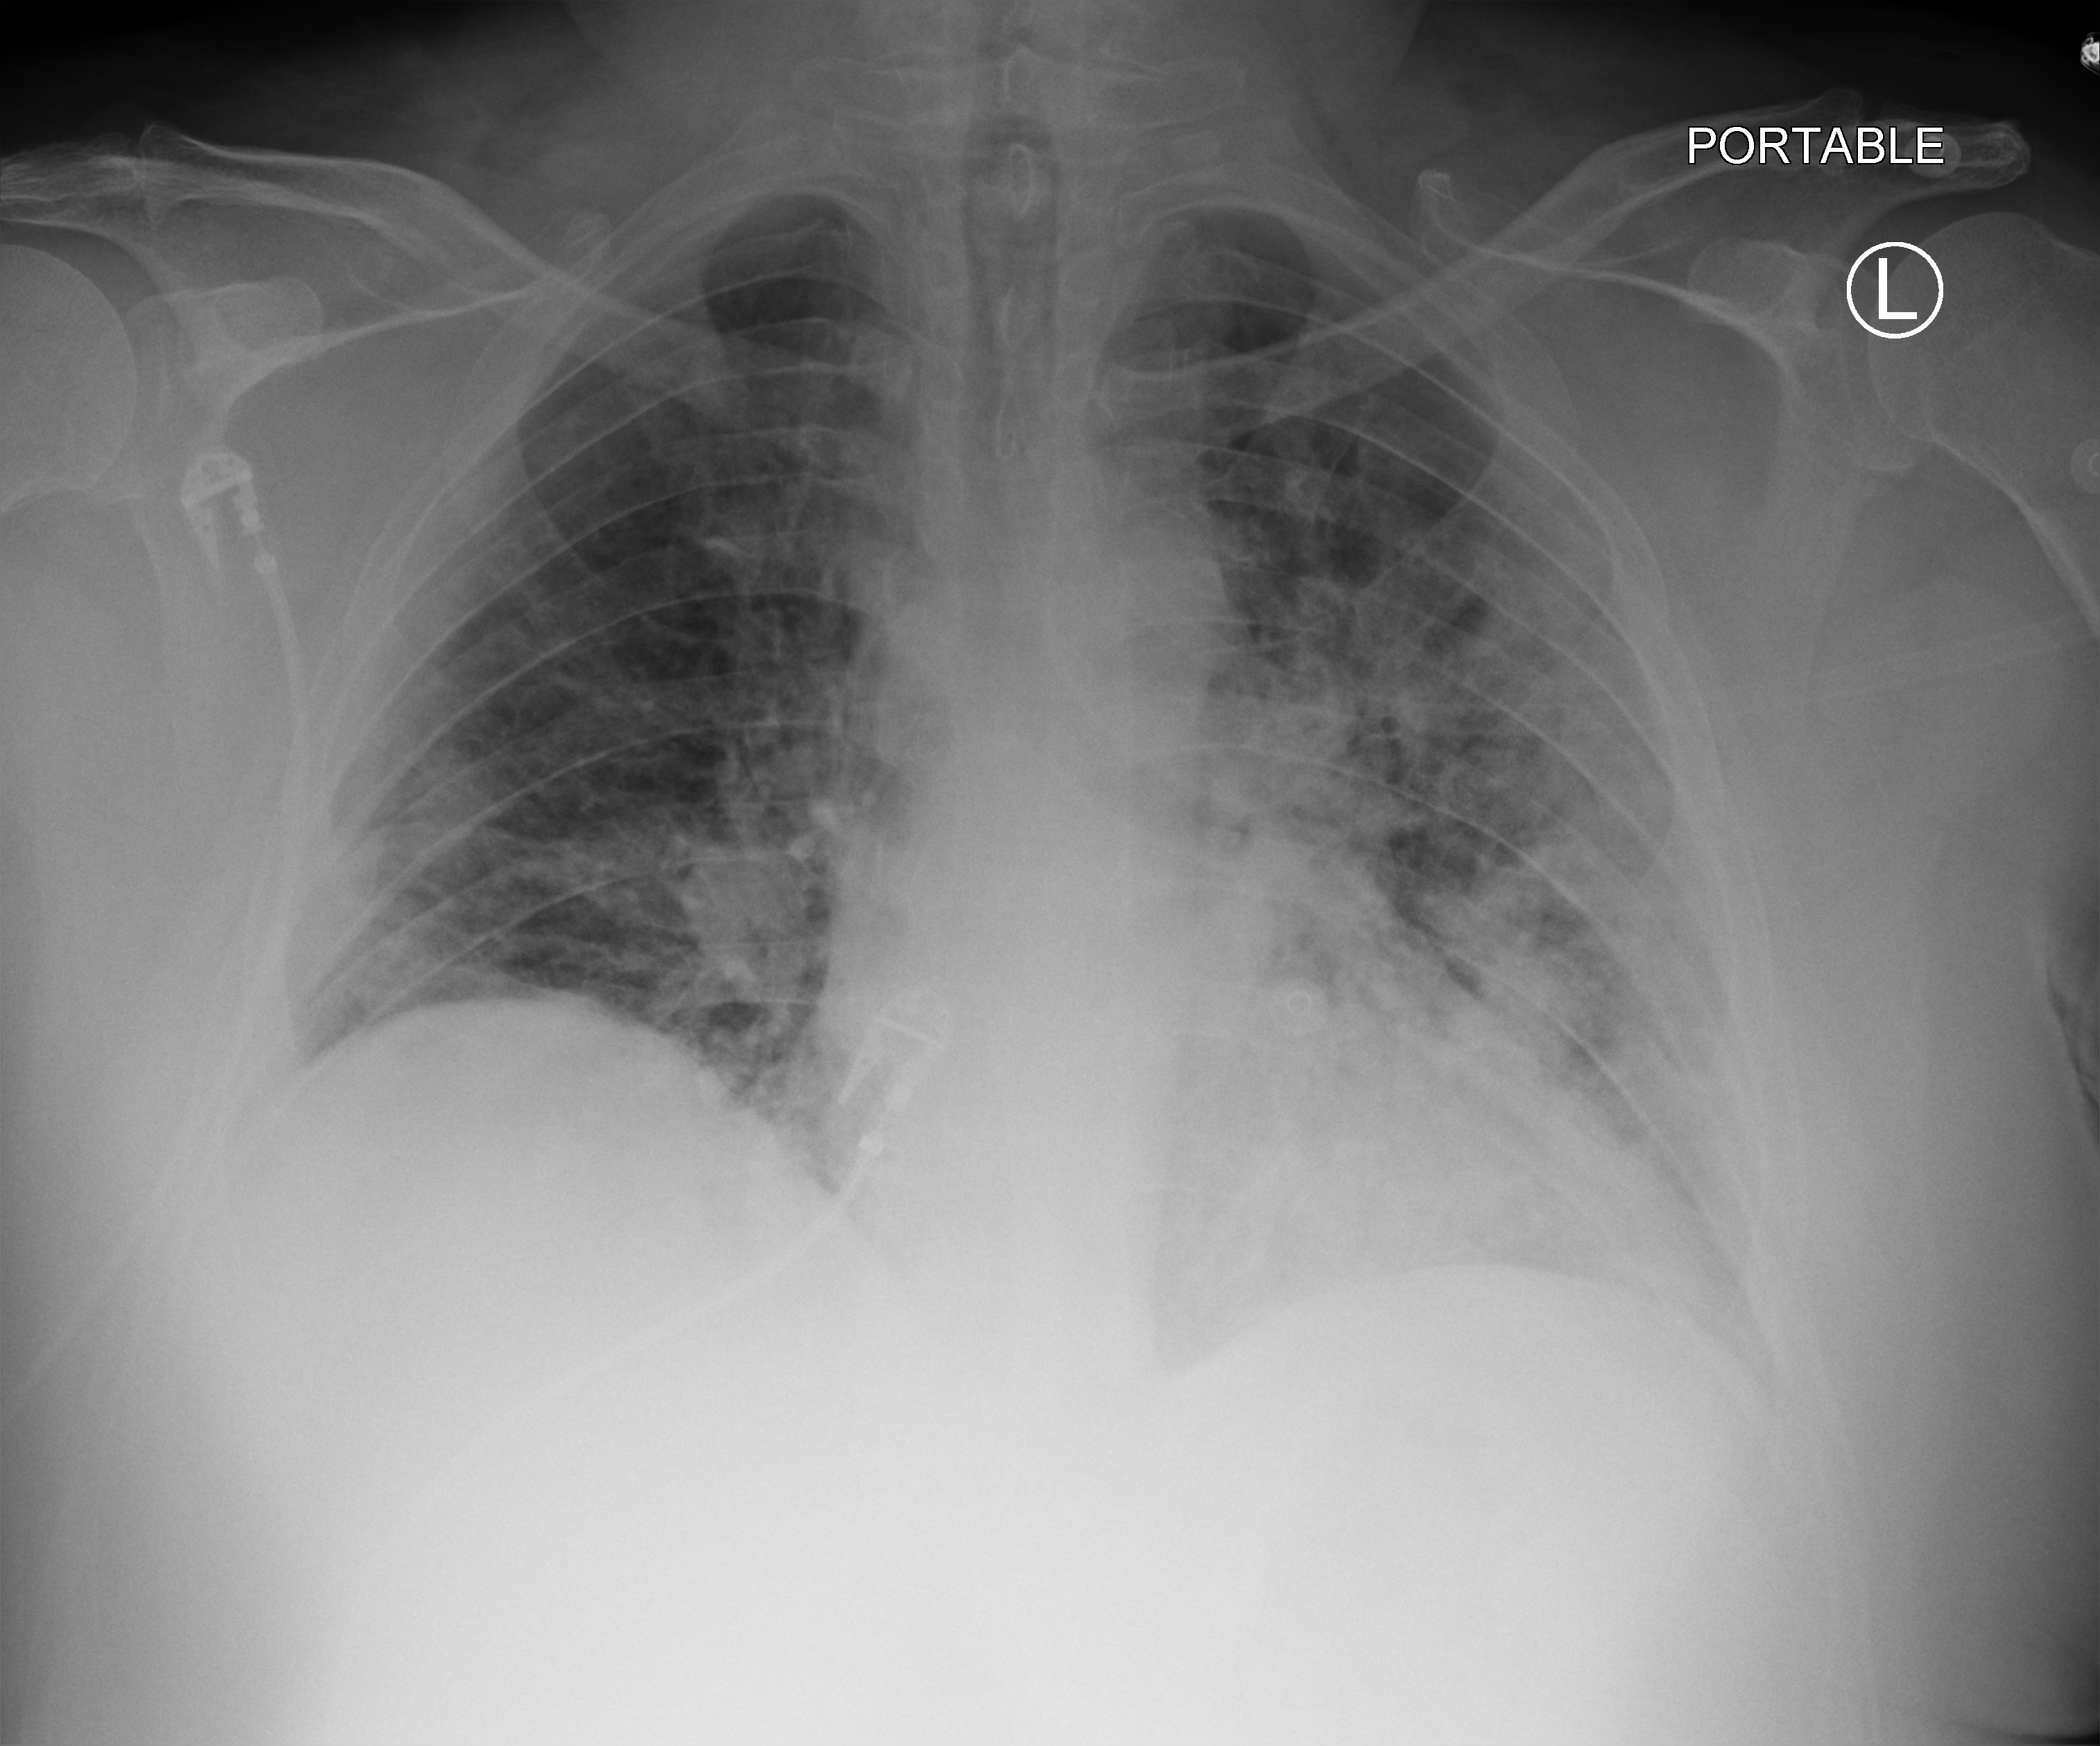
Frontal chest film.
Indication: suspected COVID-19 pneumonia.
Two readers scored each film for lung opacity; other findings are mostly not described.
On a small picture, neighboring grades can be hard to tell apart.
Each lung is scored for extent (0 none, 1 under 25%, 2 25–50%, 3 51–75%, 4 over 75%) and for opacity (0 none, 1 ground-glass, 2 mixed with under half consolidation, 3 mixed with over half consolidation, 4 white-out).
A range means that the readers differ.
Right lung extent 1–2, opacity 2; left lung extent 3–4, opacity 3. Mean totals: extent 5 of 8, opacity 5 of 8.